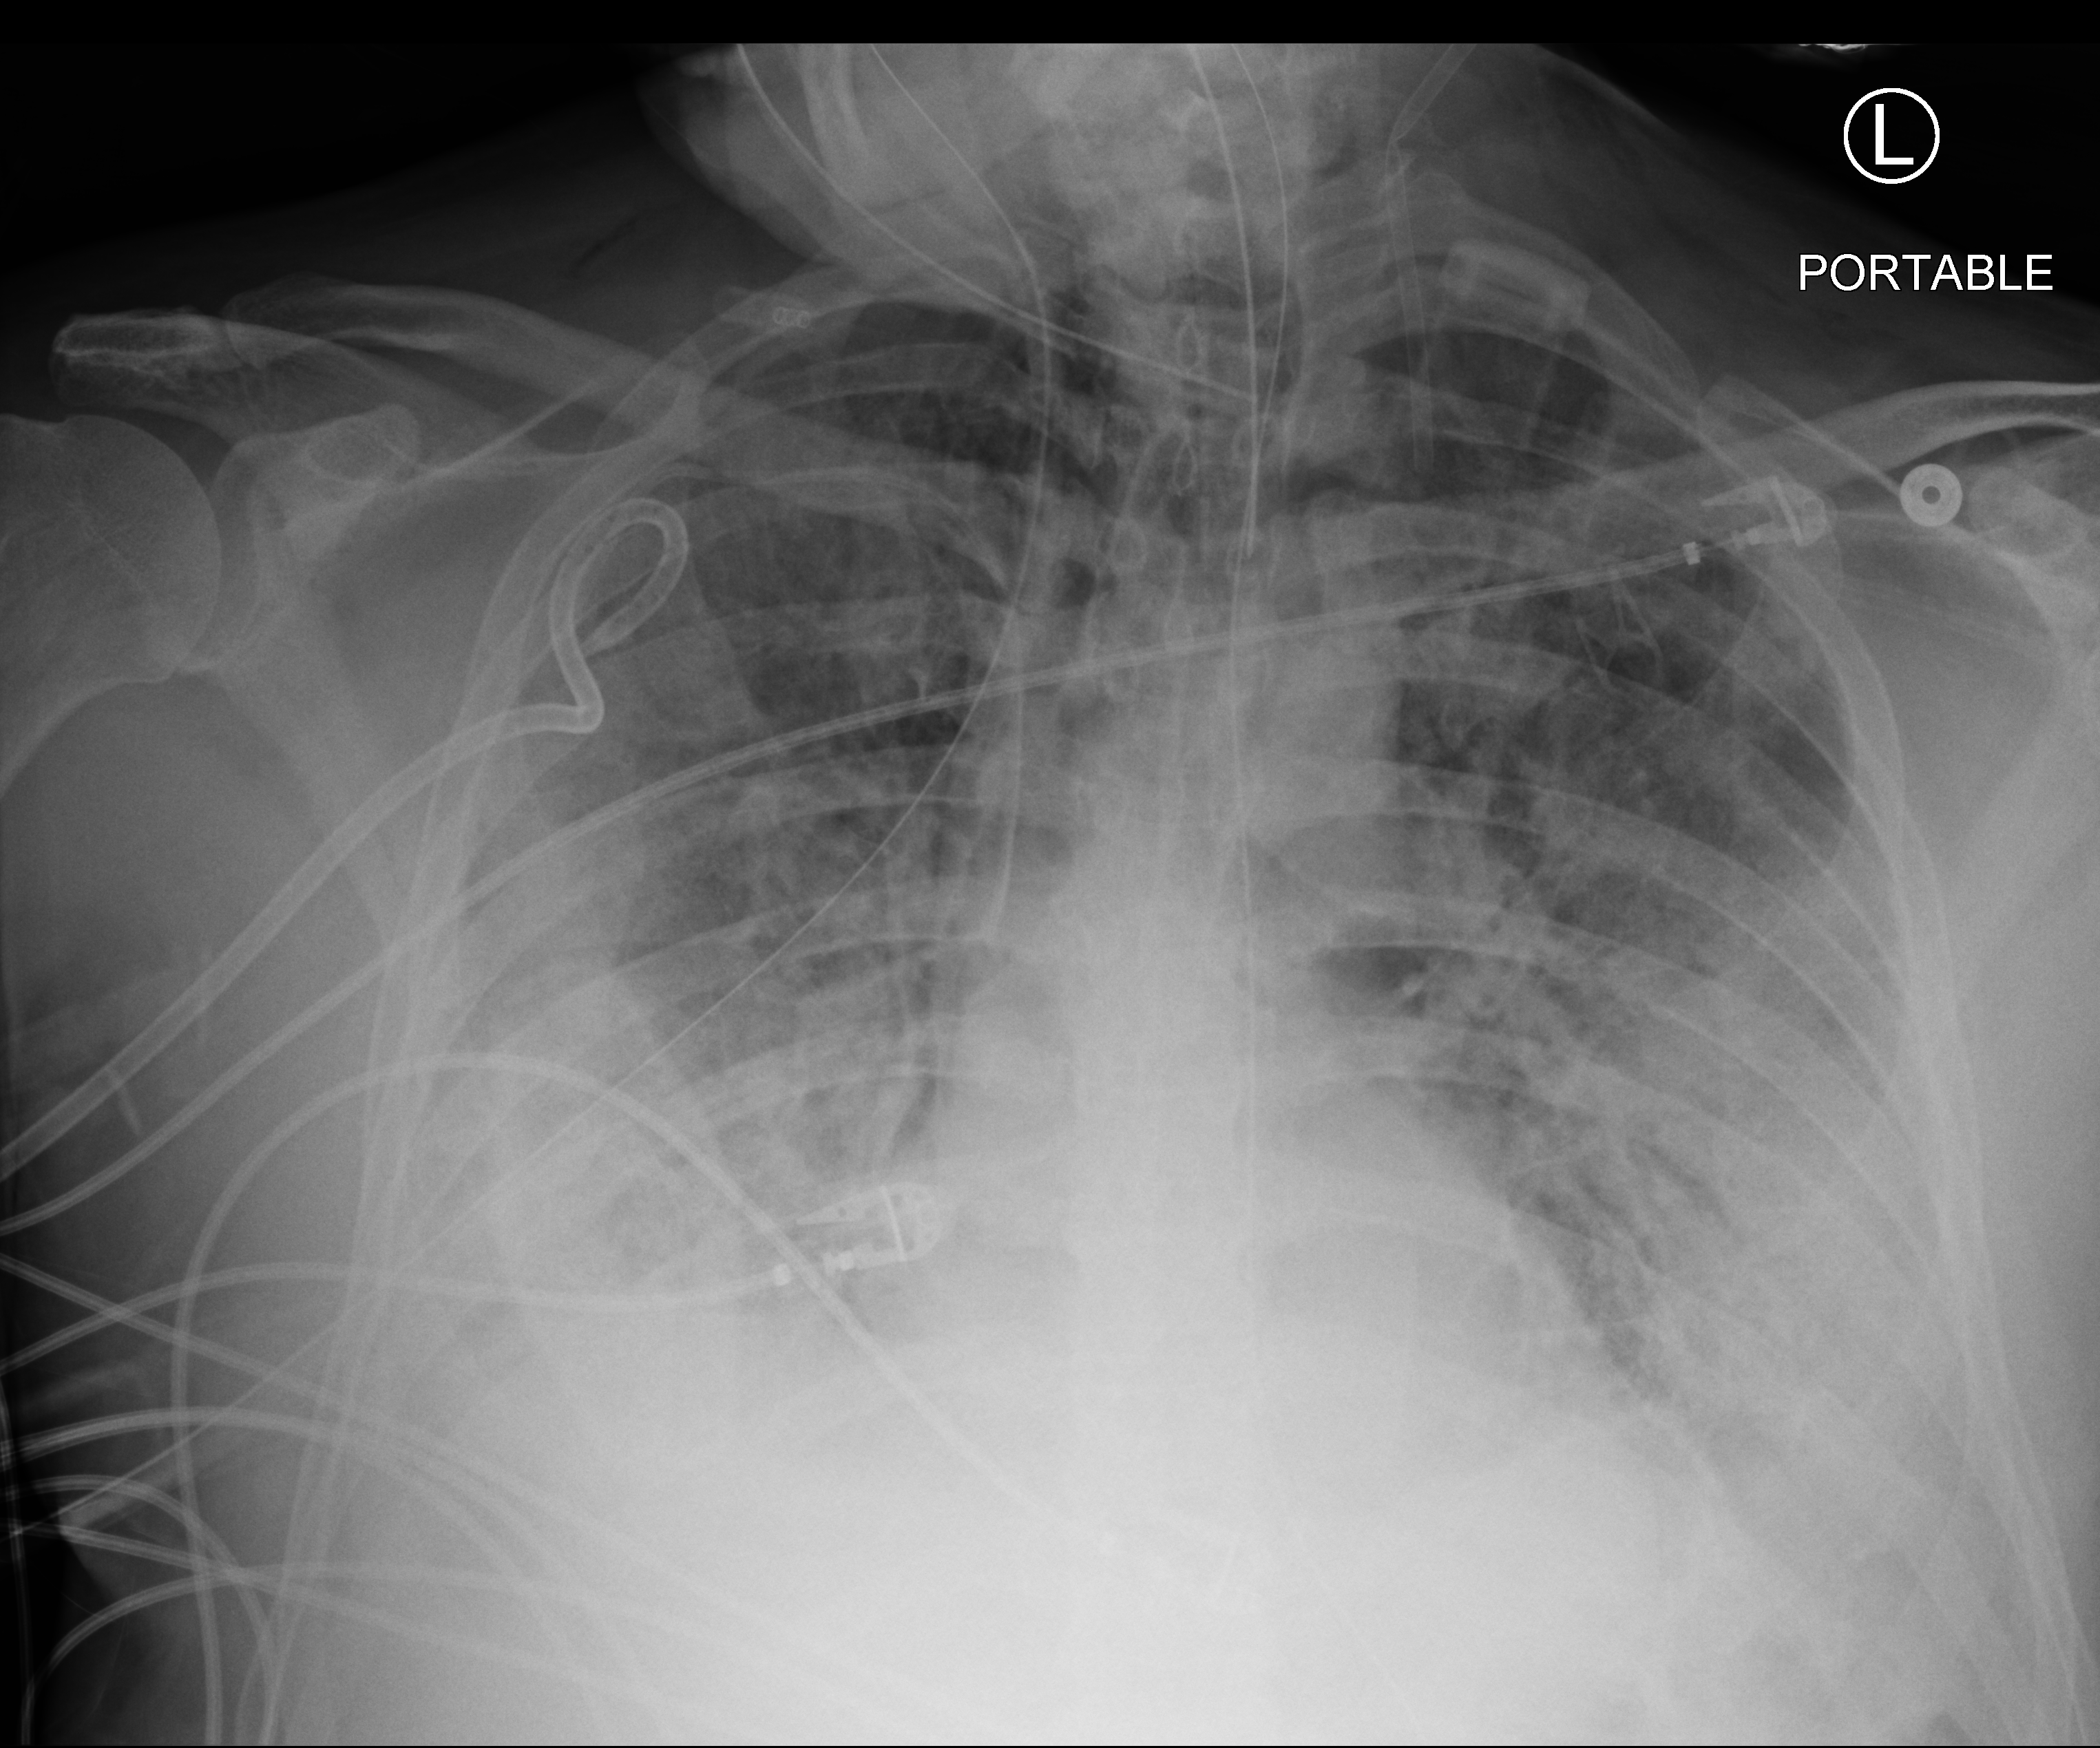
Chest X-ray, frontal view.
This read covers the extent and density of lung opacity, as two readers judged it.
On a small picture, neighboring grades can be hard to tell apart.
Right lung: mixed opacity, mostly consolidation, involving over 75%. Left lung: mixed opacity, mostly consolidation, involving over 75%.